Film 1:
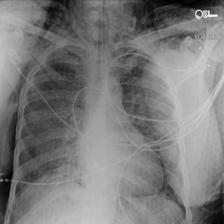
Chest X-ray, frontal view.
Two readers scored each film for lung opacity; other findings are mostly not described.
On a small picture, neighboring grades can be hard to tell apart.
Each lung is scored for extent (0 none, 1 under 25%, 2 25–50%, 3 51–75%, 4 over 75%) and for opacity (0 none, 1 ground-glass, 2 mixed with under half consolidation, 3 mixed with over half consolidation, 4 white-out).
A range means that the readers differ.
Right lung extent 3–4, opacity 3; left lung extent 3–4, opacity 3. Mean totals: extent 7 of 8, opacity 6 of 8.
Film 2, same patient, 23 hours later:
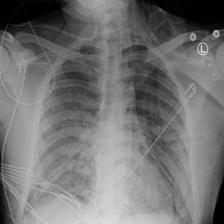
Right lung extent 3, opacity 3; left lung extent 3, opacity 2–3. Mean totals: extent 6 of 8, opacity 5.5 of 8.
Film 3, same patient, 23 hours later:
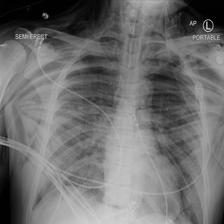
Right lung extent 3, opacity 1–2; left lung extent 3, opacity 1–2. Mean totals: extent 6 of 8, opacity 3 of 8.
From the first film to the last, mean total extent fell from 7 to 6 of 8.